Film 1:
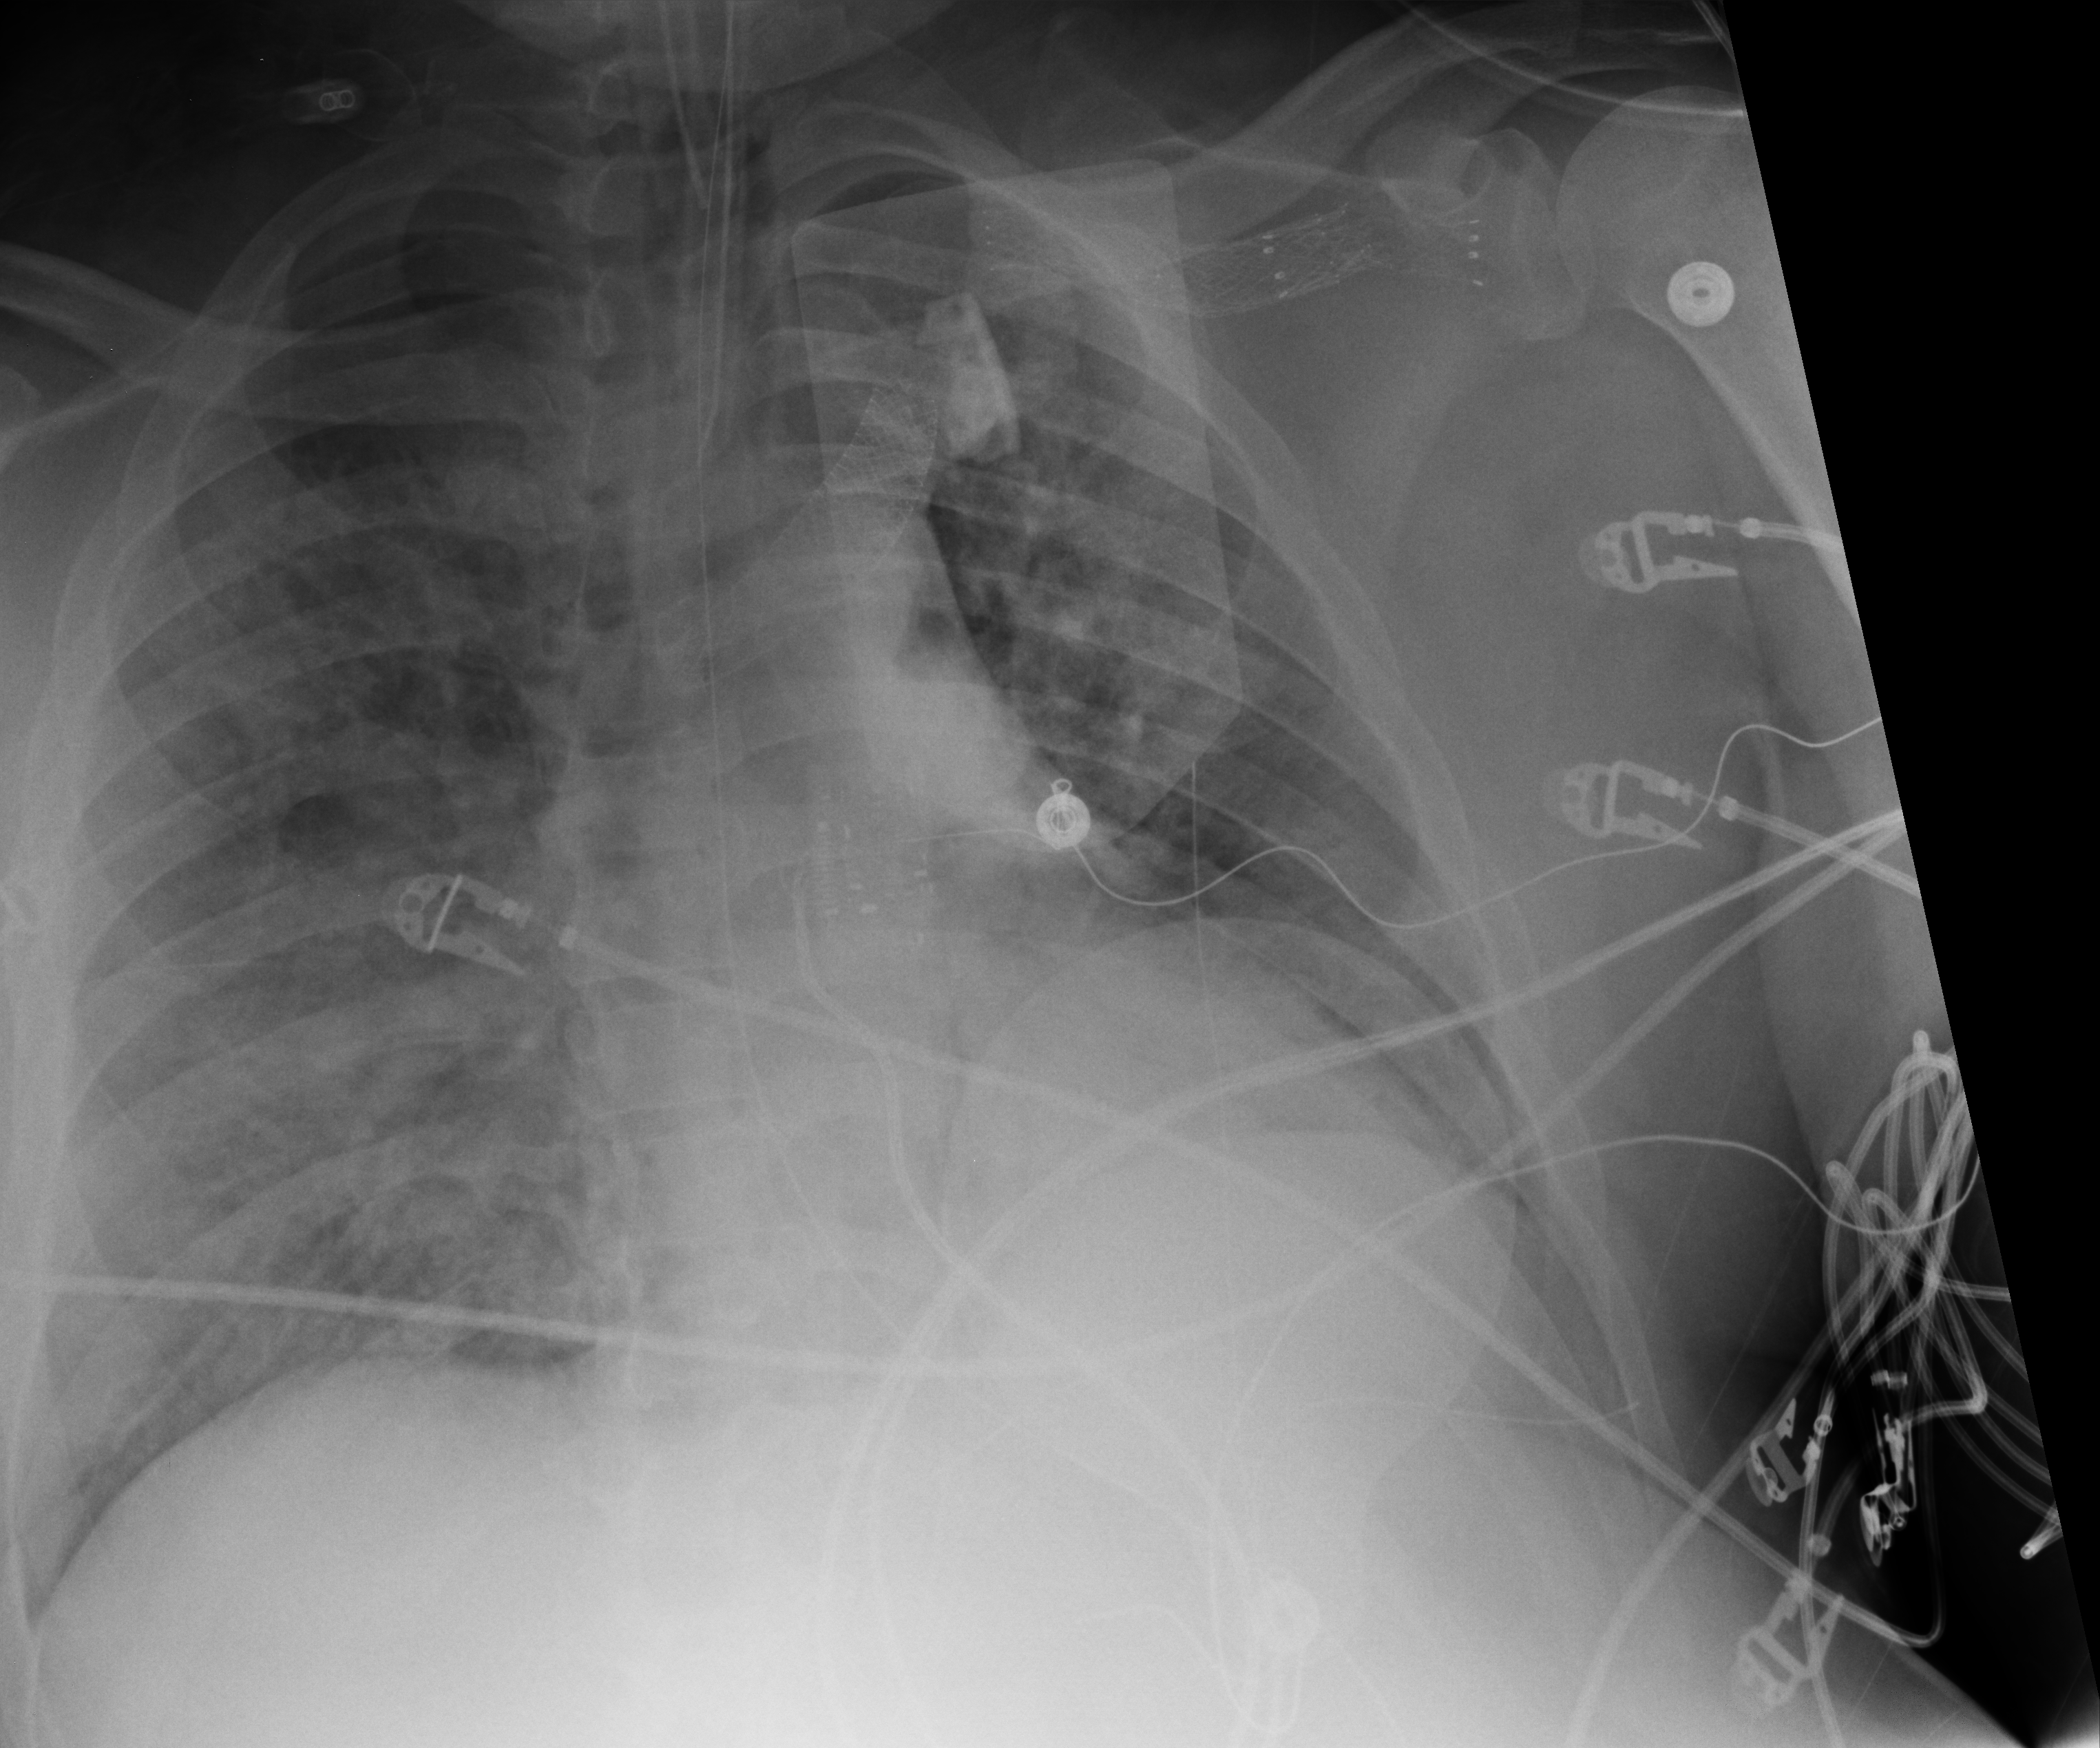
Frontal chest radiograph.
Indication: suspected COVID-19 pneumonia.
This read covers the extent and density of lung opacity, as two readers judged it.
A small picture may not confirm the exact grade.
Right lung: mixed opacity, mostly ground-glass, involving over 75%. Left lung: one reader saw ground-glass opacity, involving 25–50%; the other saw mixed opacity, mostly ground-glass, involving 51–75%.
Note: pacer pads limit evaluation.
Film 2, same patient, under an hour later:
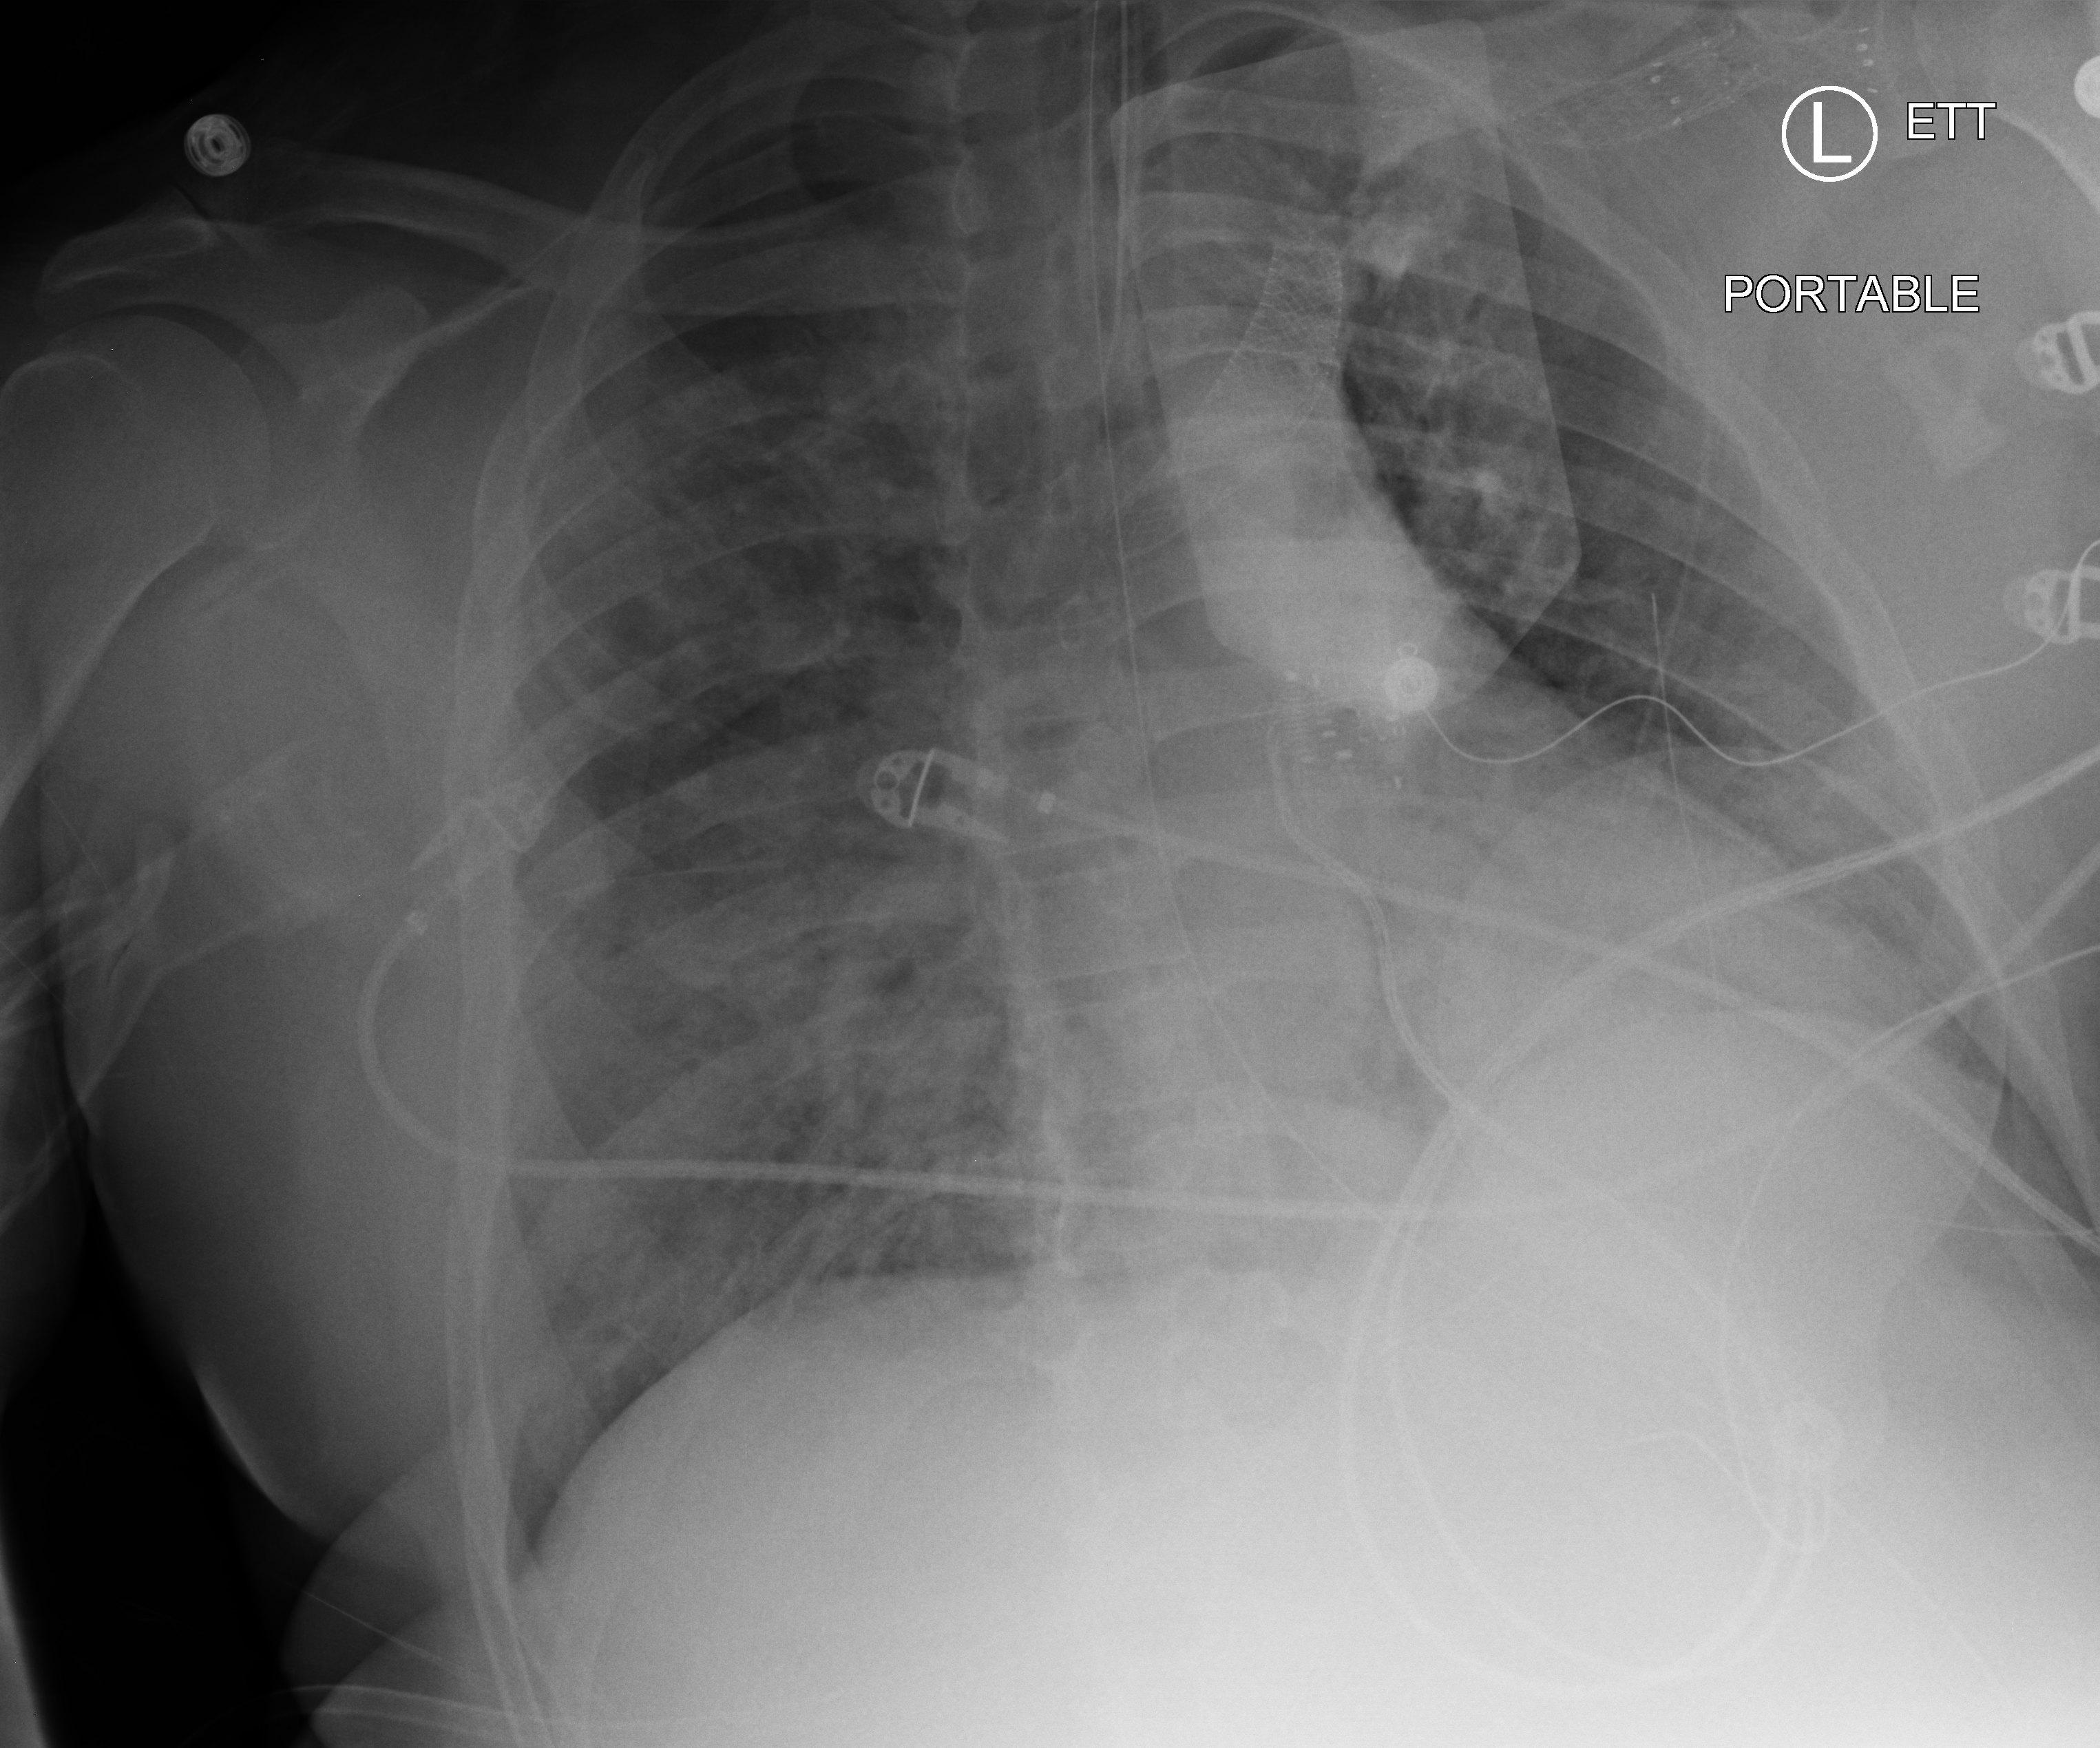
Right lung: mixed opacity, mostly consolidation, involving over 75%. Left lung: mixed opacity, mostly ground-glass, involving 51–100% (readers differ).
Note: pacer pads limit evaluation of the left lung.
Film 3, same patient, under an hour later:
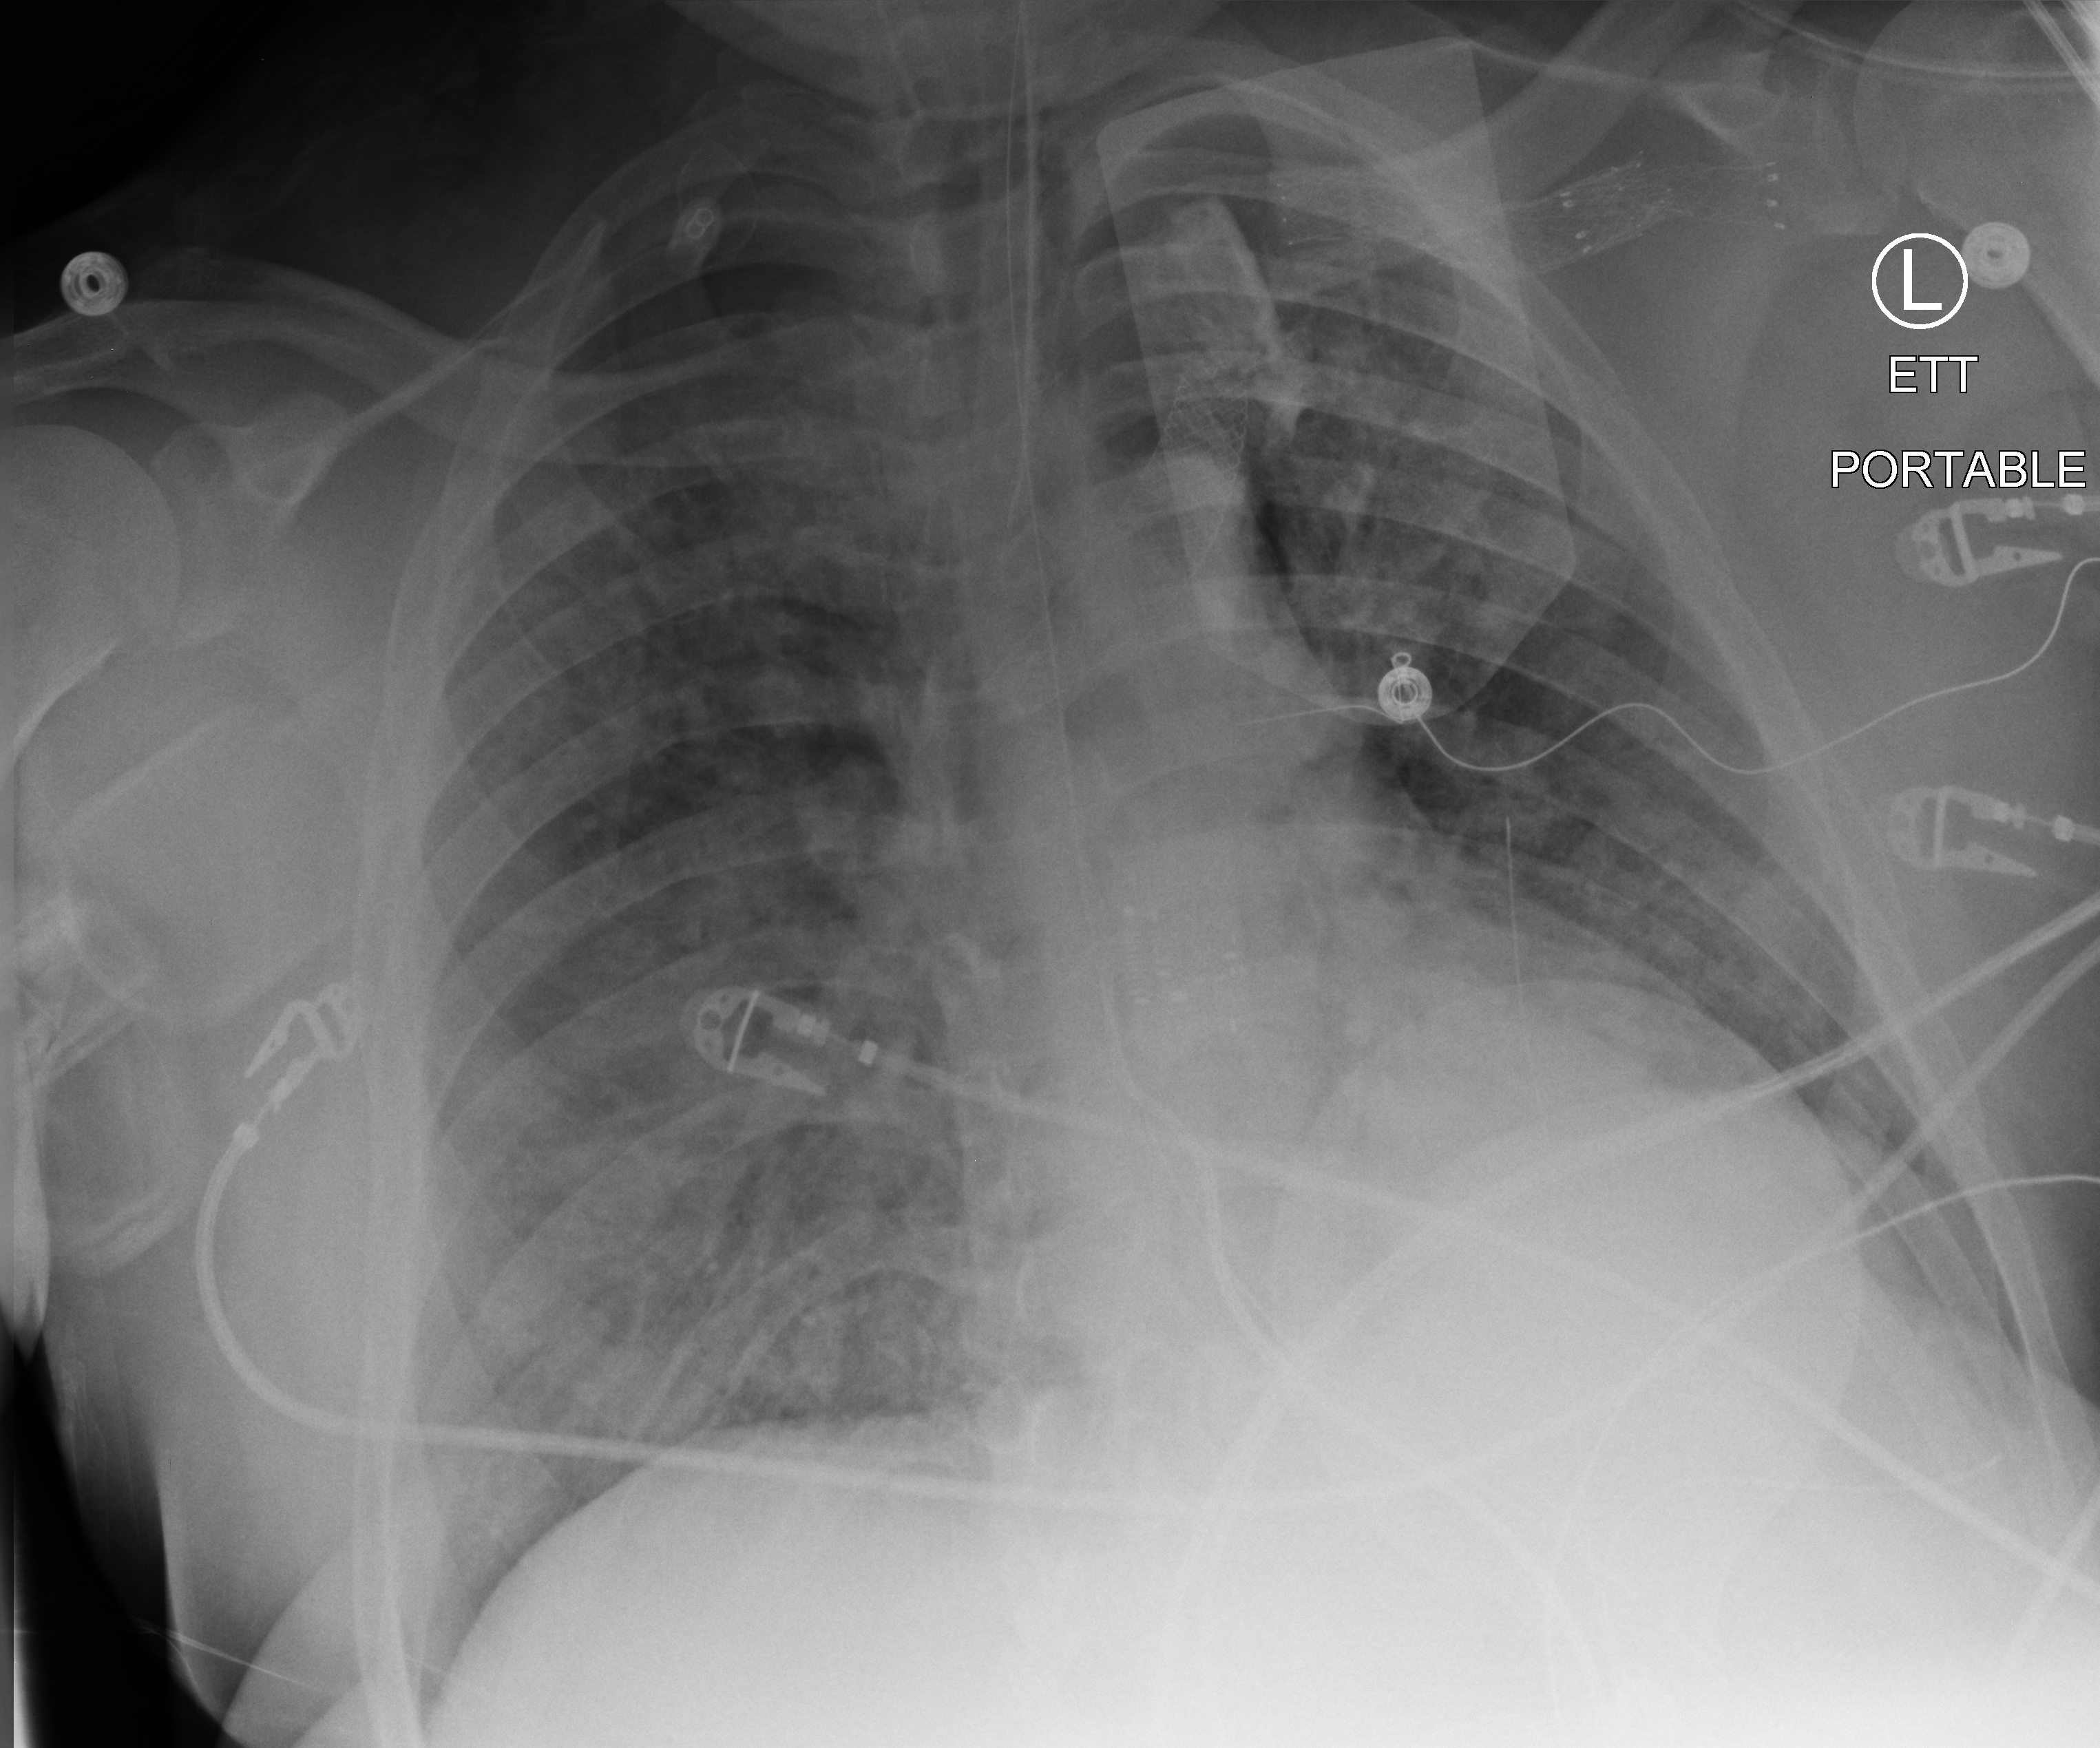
Right lung: mixed opacity, mostly ground-glass, involving over 75%. Left lung: mixed opacity, mostly ground-glass, involving 51–100% (readers differ).
From the first film to the last, mean total extent rose from 6.5 to 7.5 of 8.